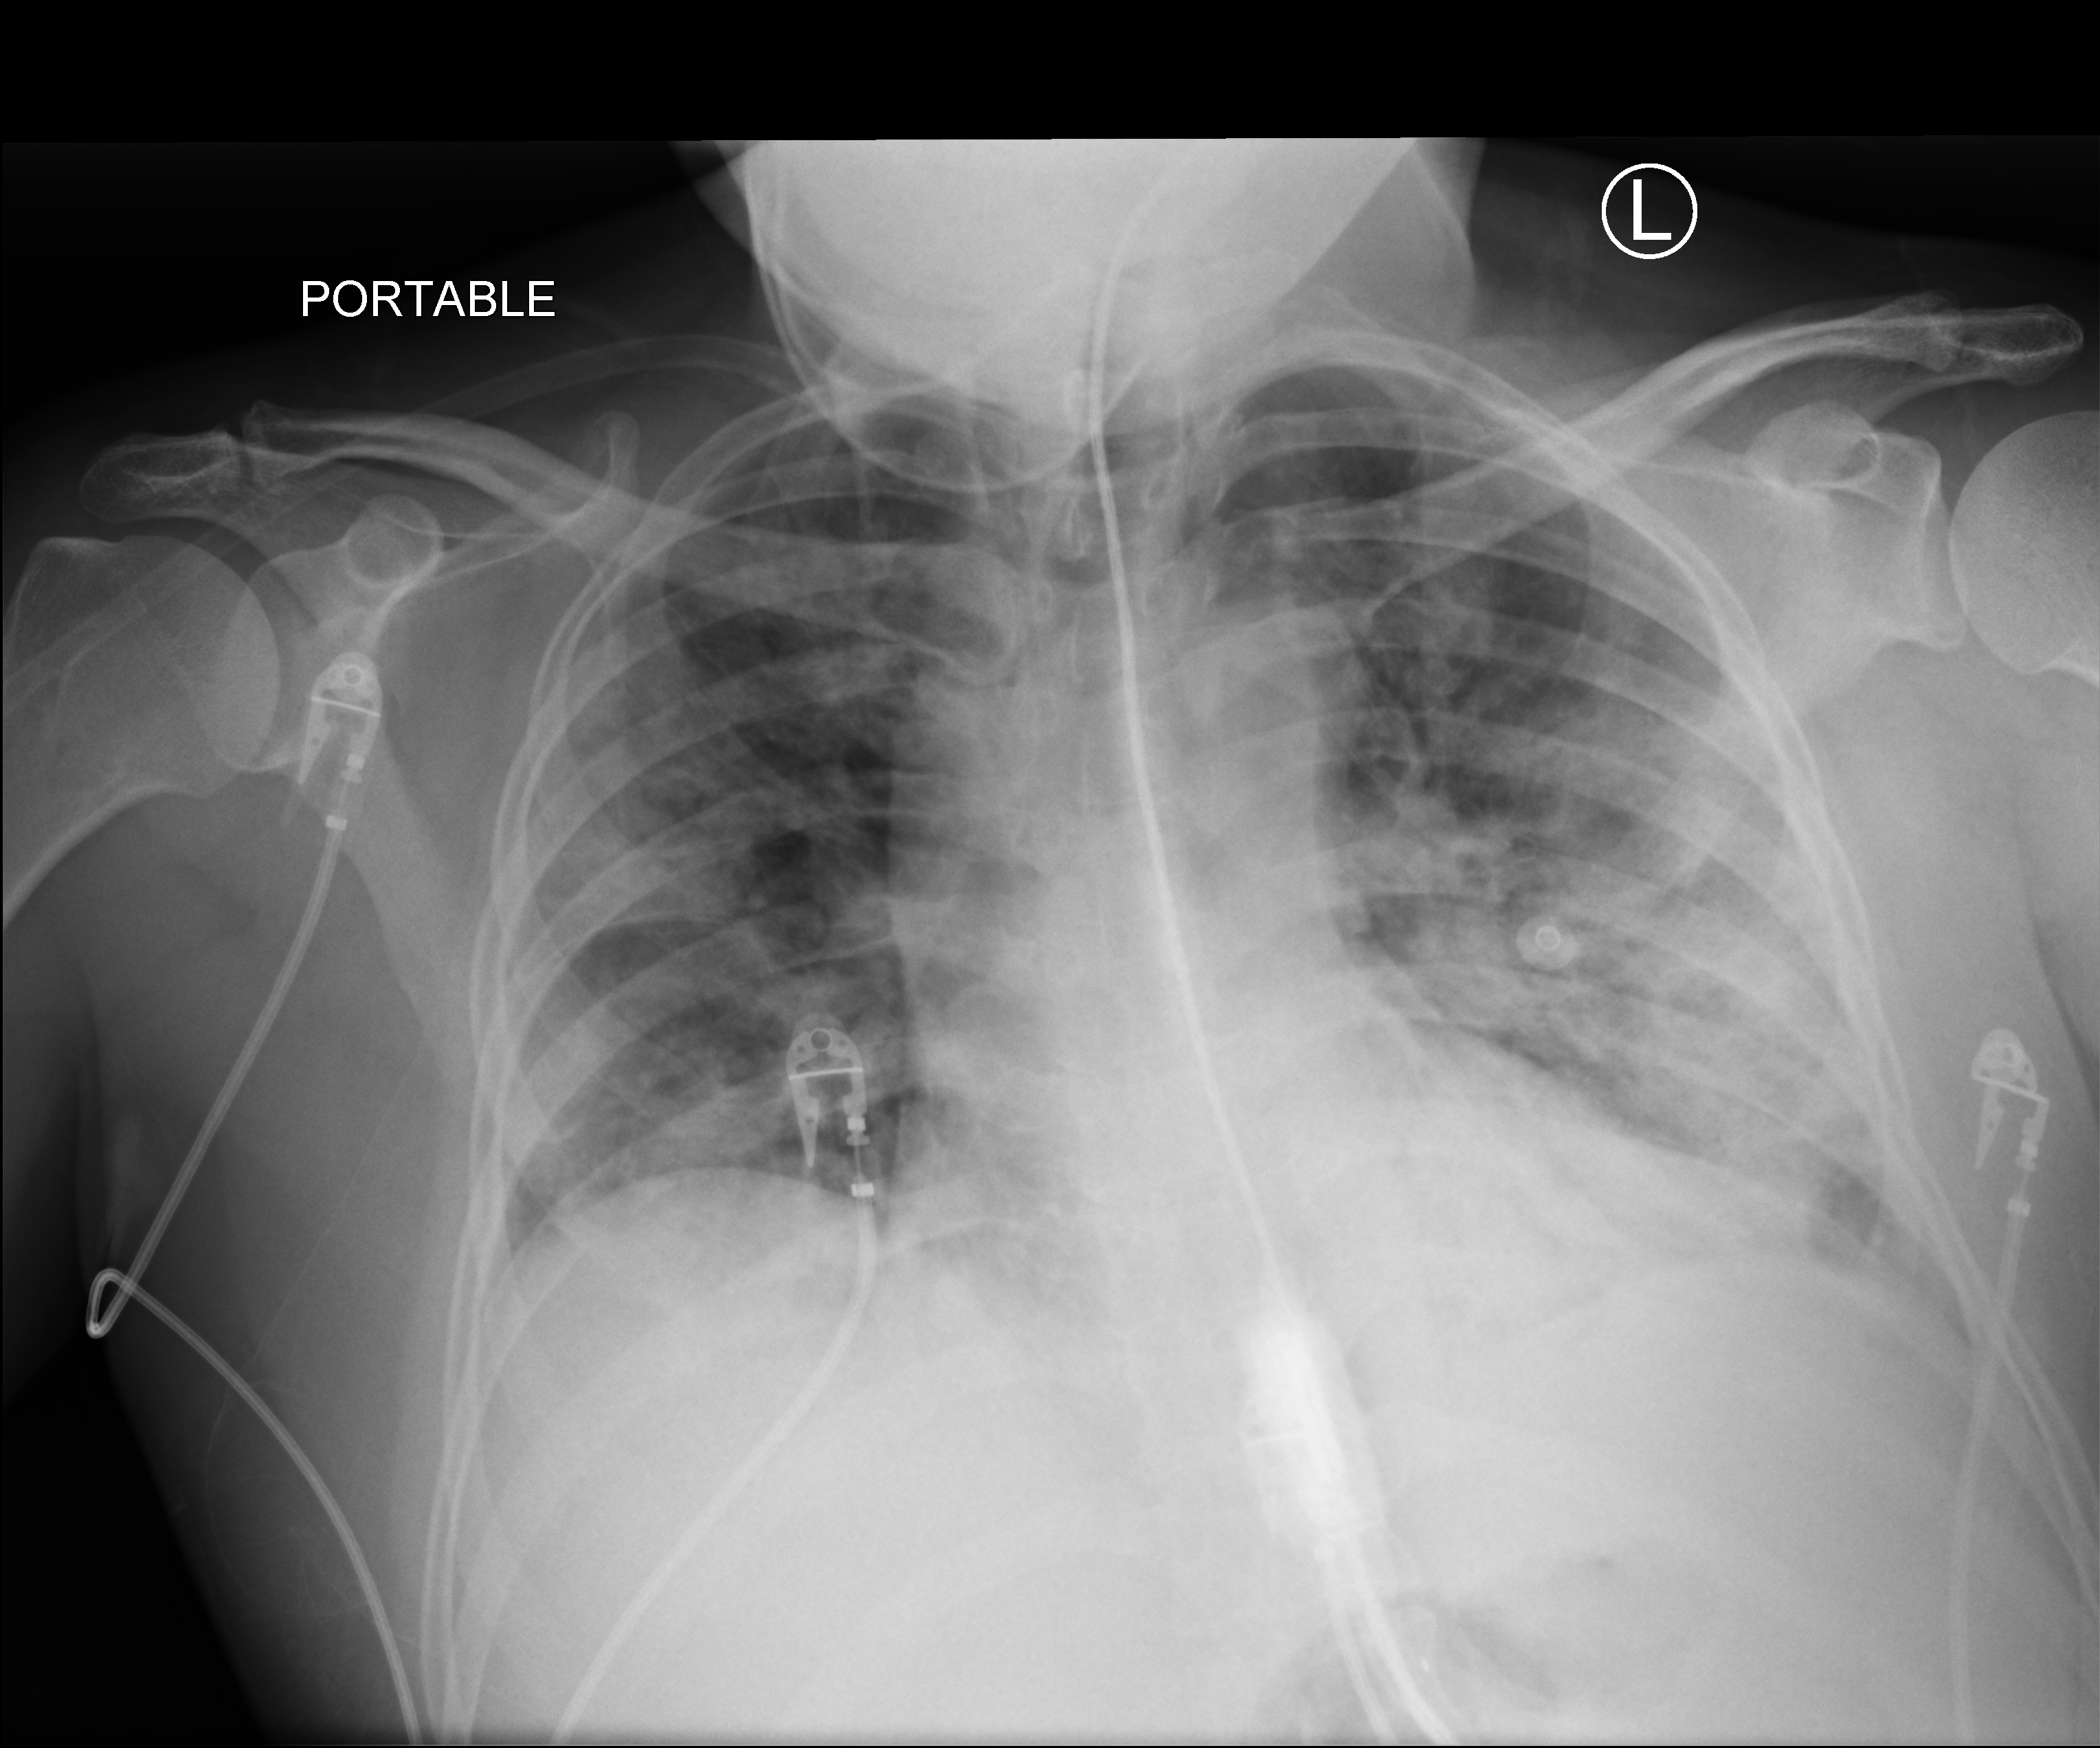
Frontal chest film.
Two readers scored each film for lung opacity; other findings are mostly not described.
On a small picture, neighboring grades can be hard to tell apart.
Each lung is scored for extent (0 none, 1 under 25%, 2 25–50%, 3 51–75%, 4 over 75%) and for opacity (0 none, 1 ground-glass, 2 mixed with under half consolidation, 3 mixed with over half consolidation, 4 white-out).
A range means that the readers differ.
Right lung extent 3, opacity 2–3; left lung extent 3, opacity 3. Mean totals: extent 6 of 8, opacity 5.5 of 8.